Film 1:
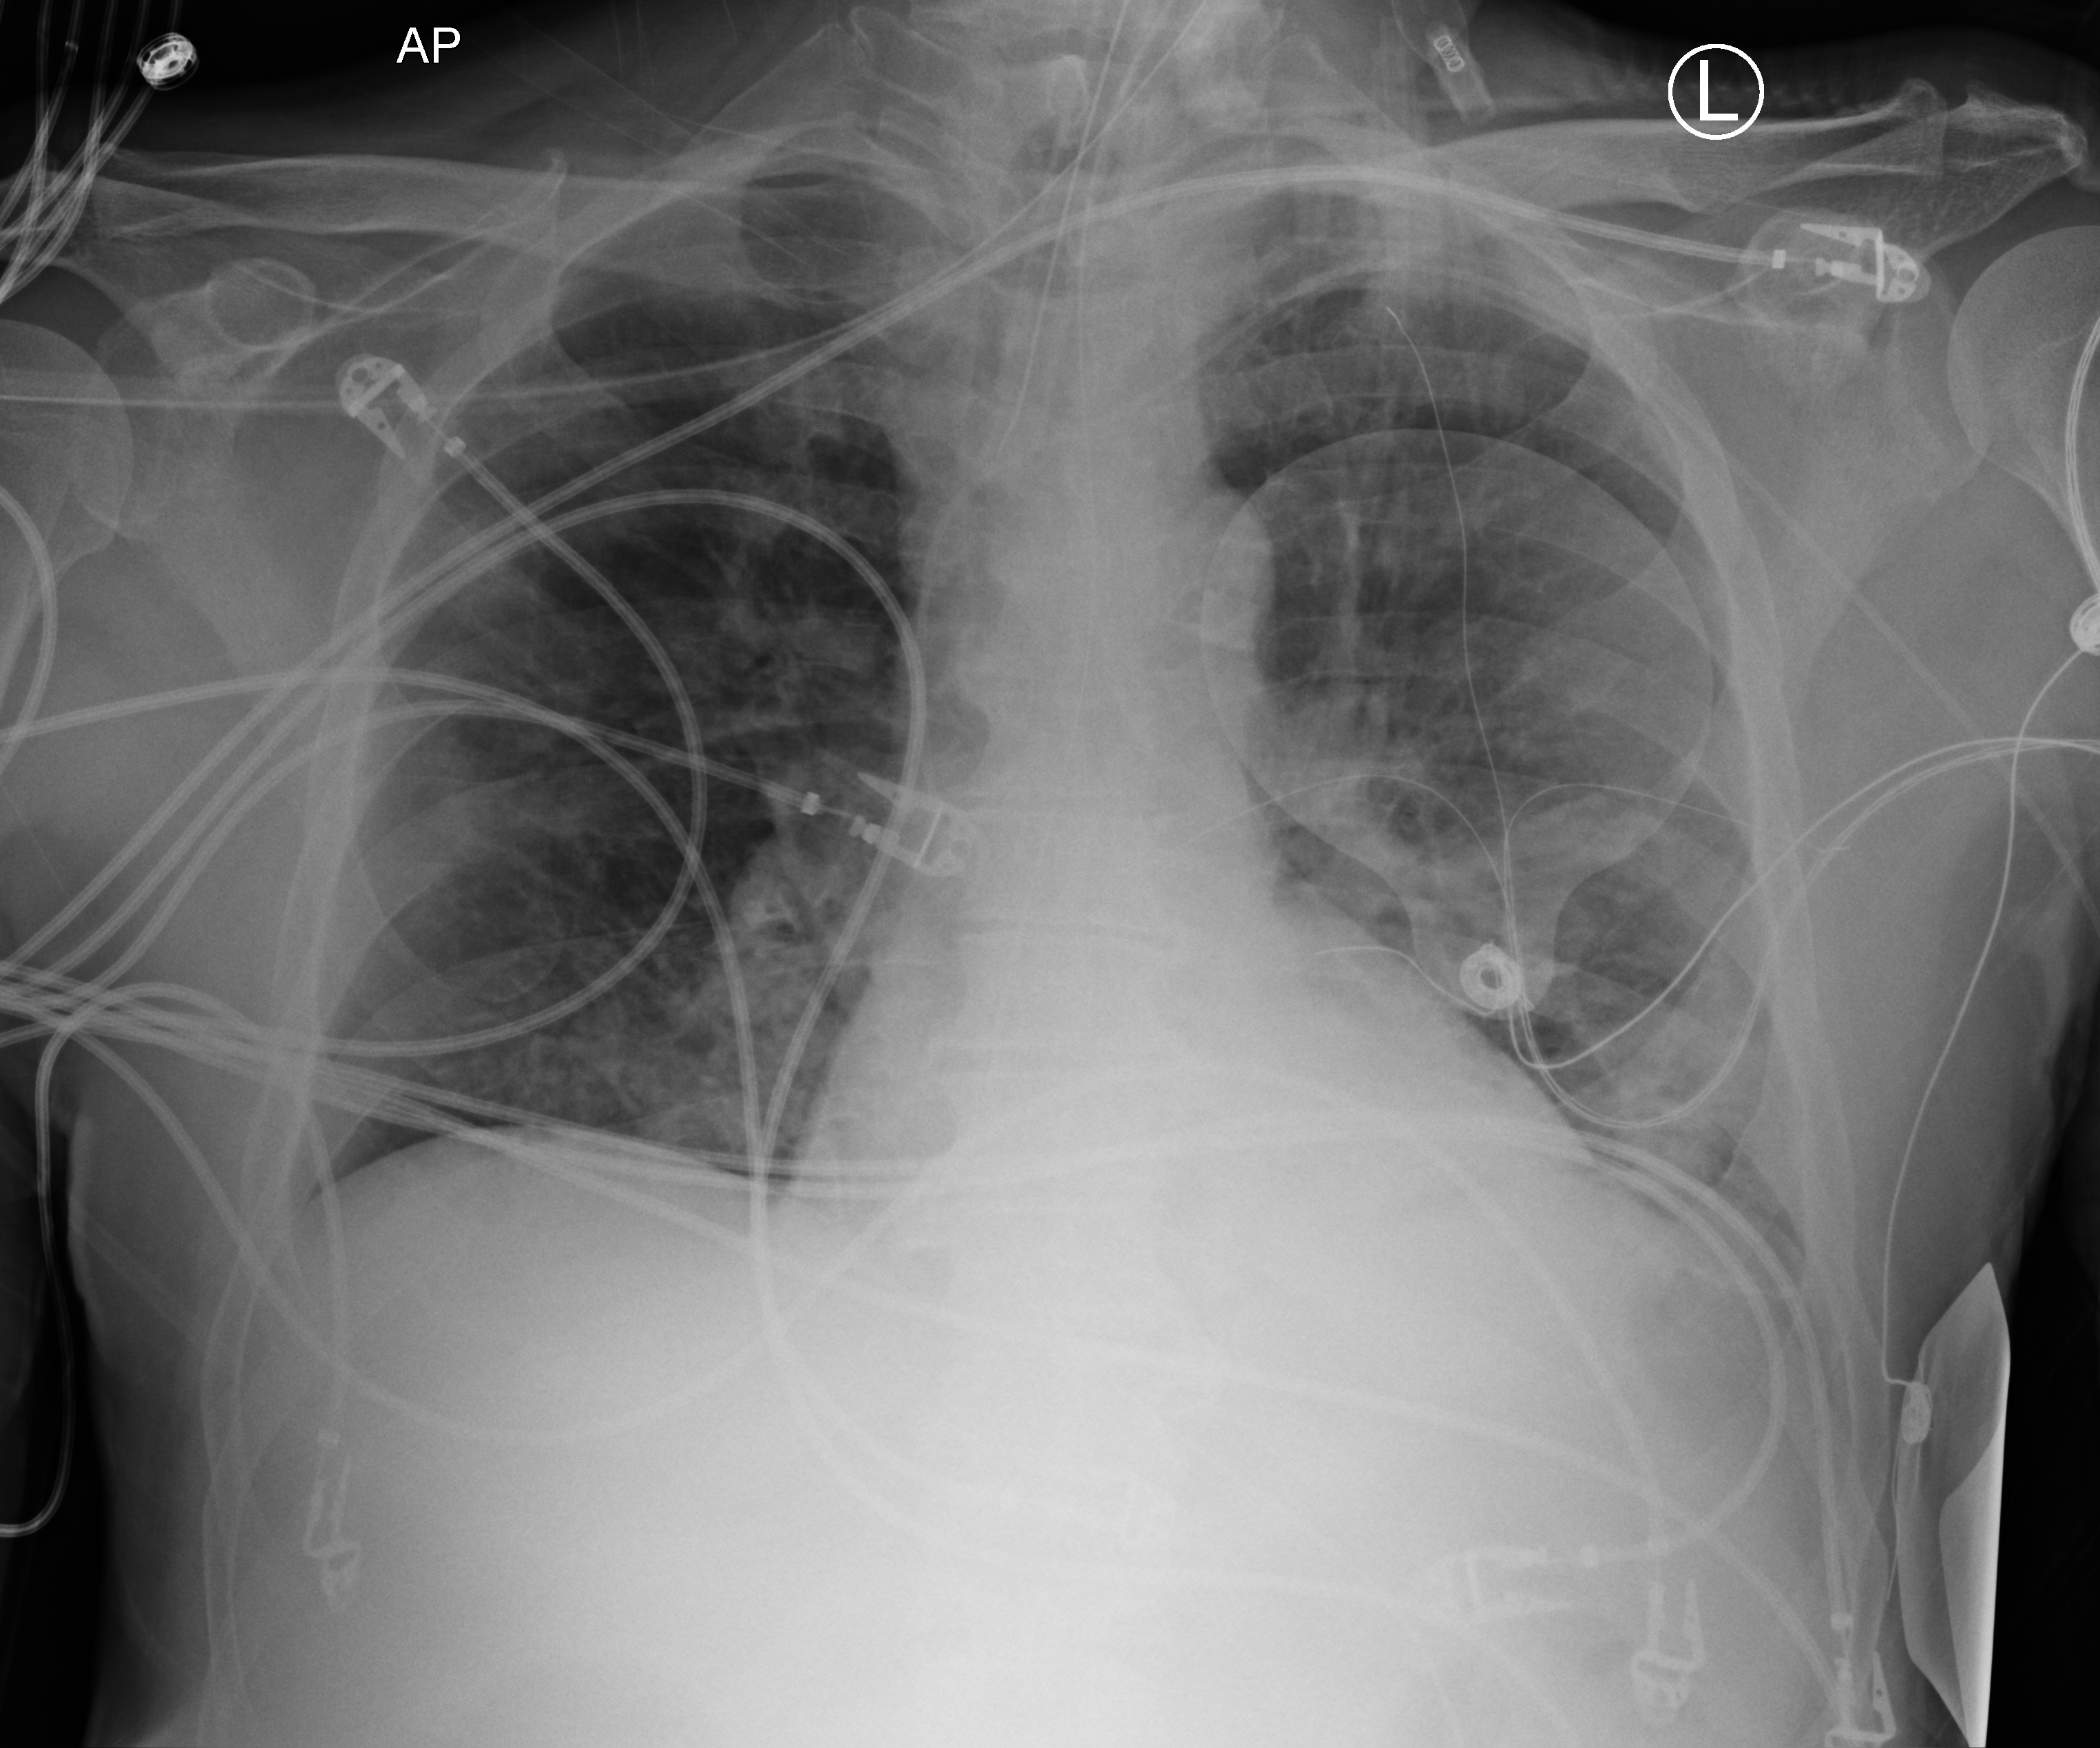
Chest X-ray, frontal view.
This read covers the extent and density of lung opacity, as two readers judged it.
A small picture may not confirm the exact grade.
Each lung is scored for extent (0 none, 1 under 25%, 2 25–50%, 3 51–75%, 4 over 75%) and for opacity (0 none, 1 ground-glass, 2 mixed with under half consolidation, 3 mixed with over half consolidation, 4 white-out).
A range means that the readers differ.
Right lung extent 2–3, opacity 2; left lung extent 2, opacity 2. Mean totals: extent 4.5 of 8, opacity 4 of 8.
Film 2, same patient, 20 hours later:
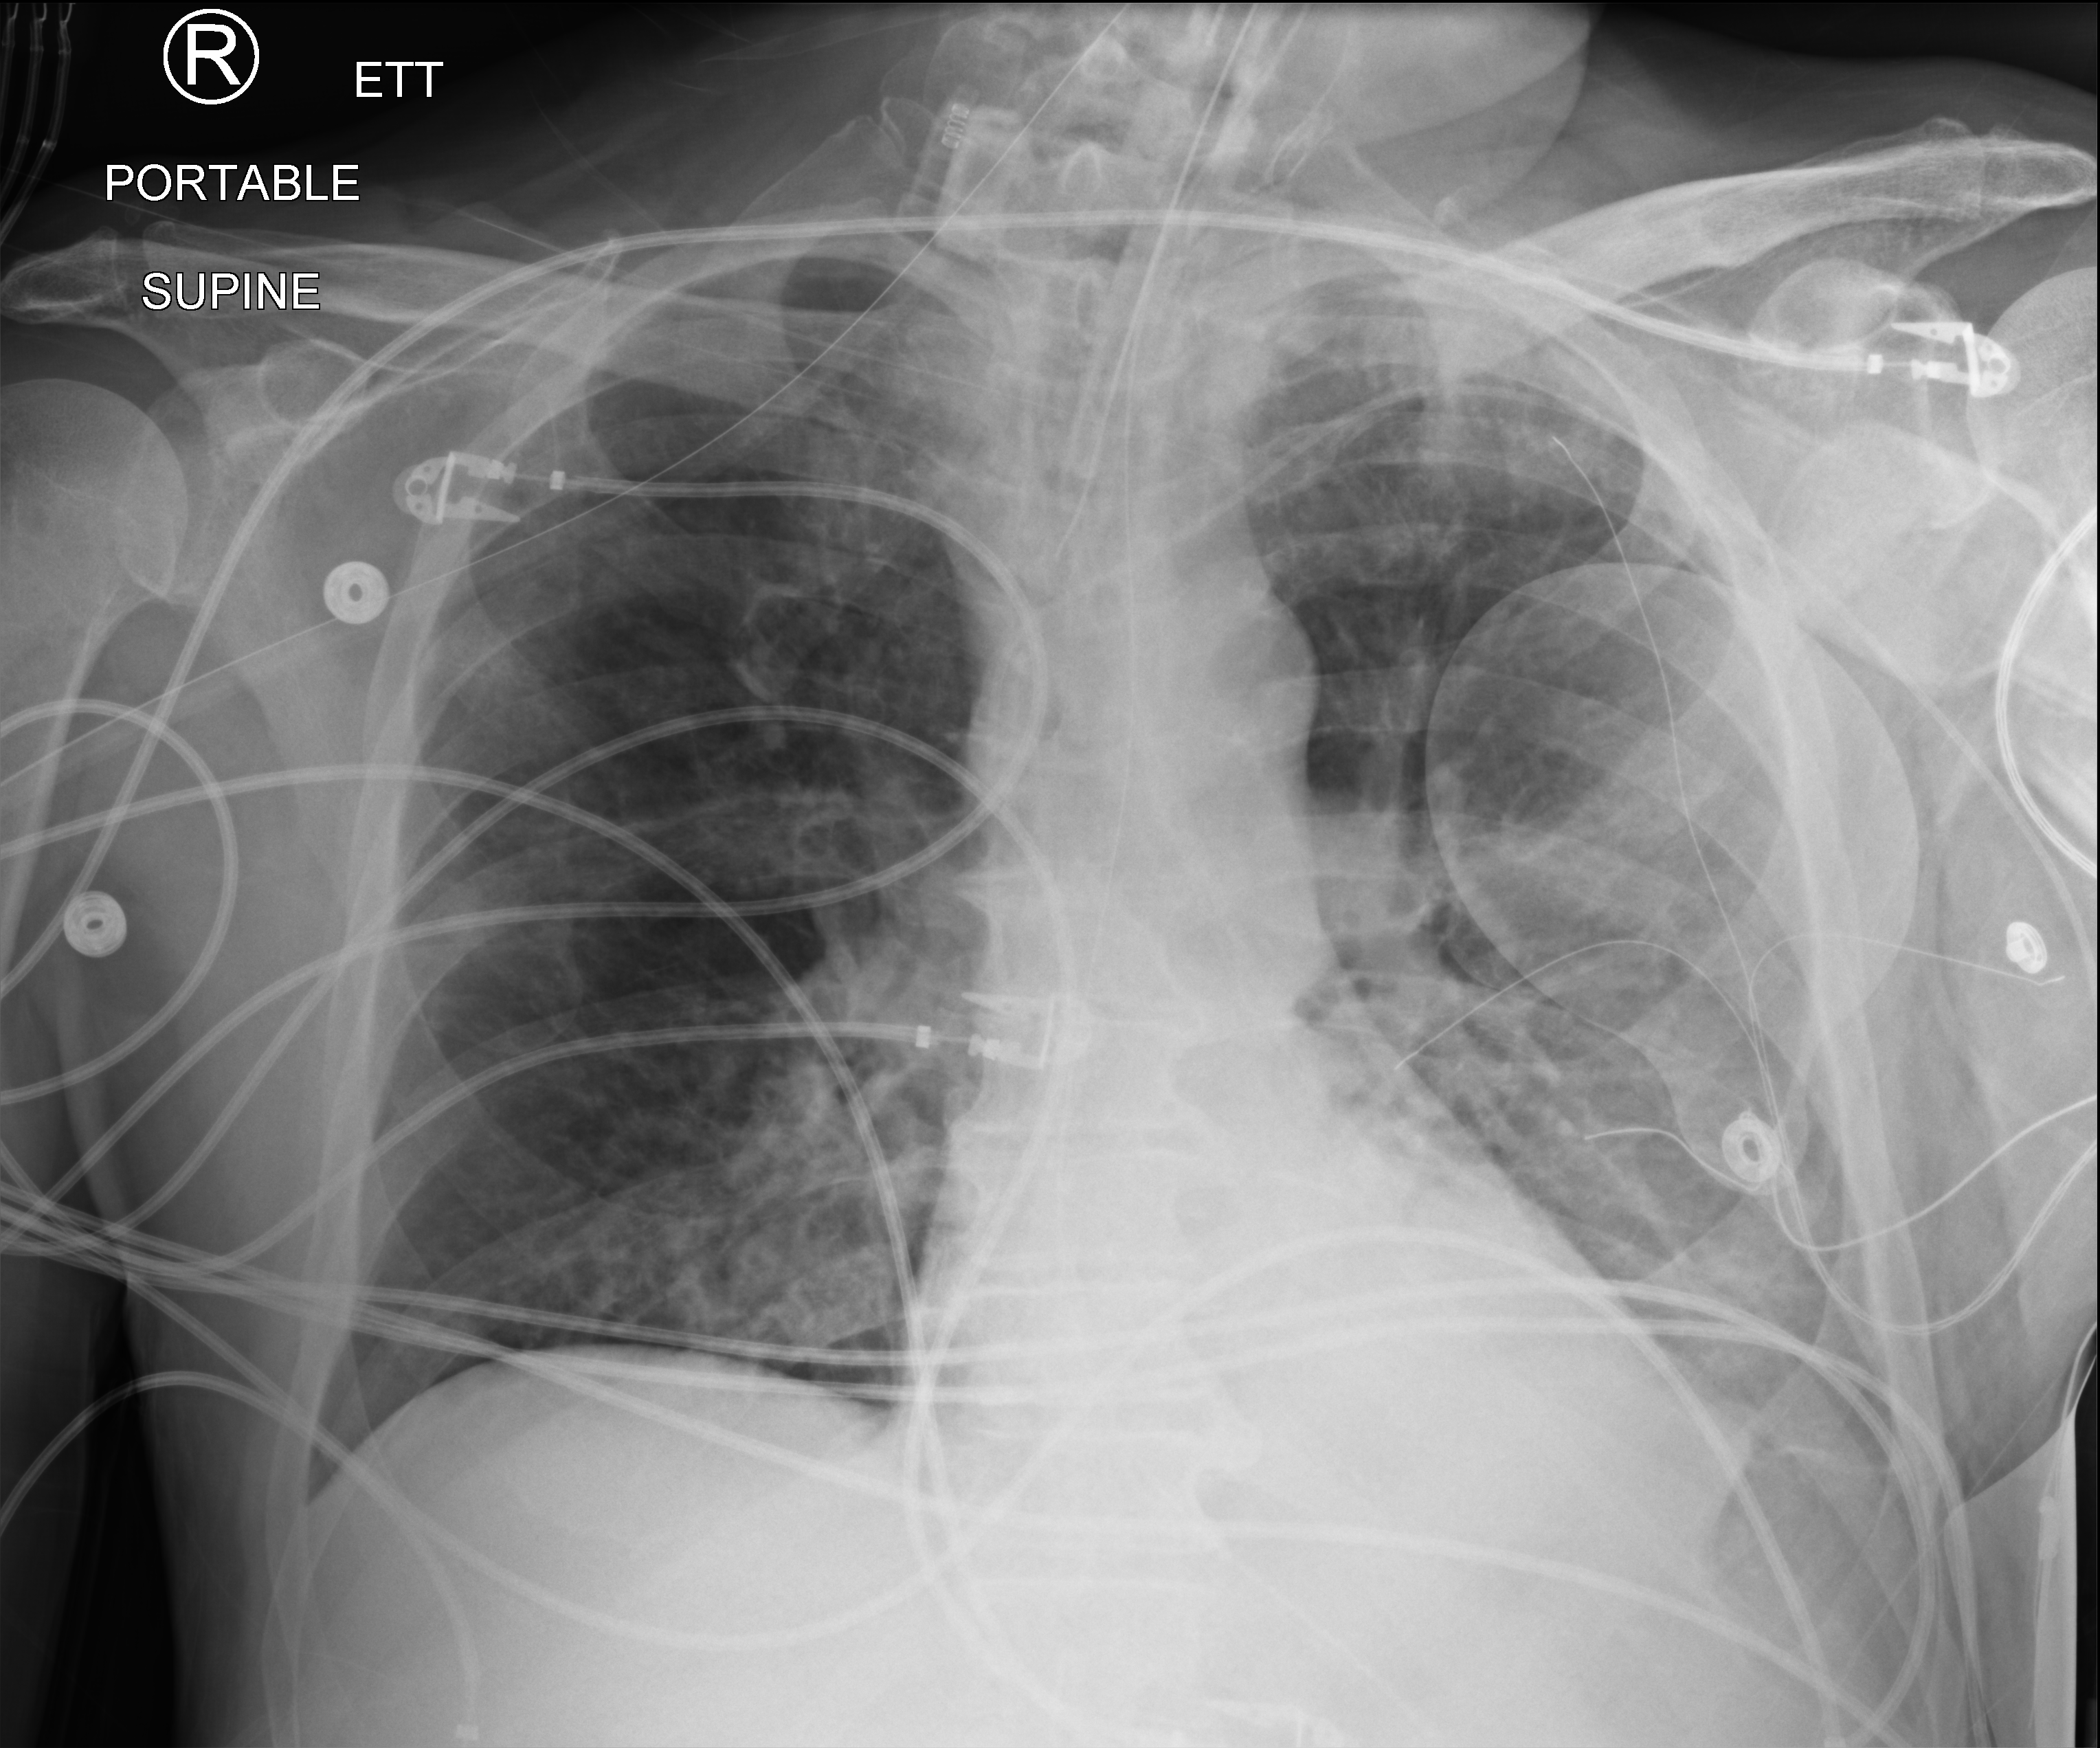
Right lung extent 2–3, opacity 2; left lung extent 4, opacity 2. Mean totals: extent 6.5 of 8, opacity 4 of 8.
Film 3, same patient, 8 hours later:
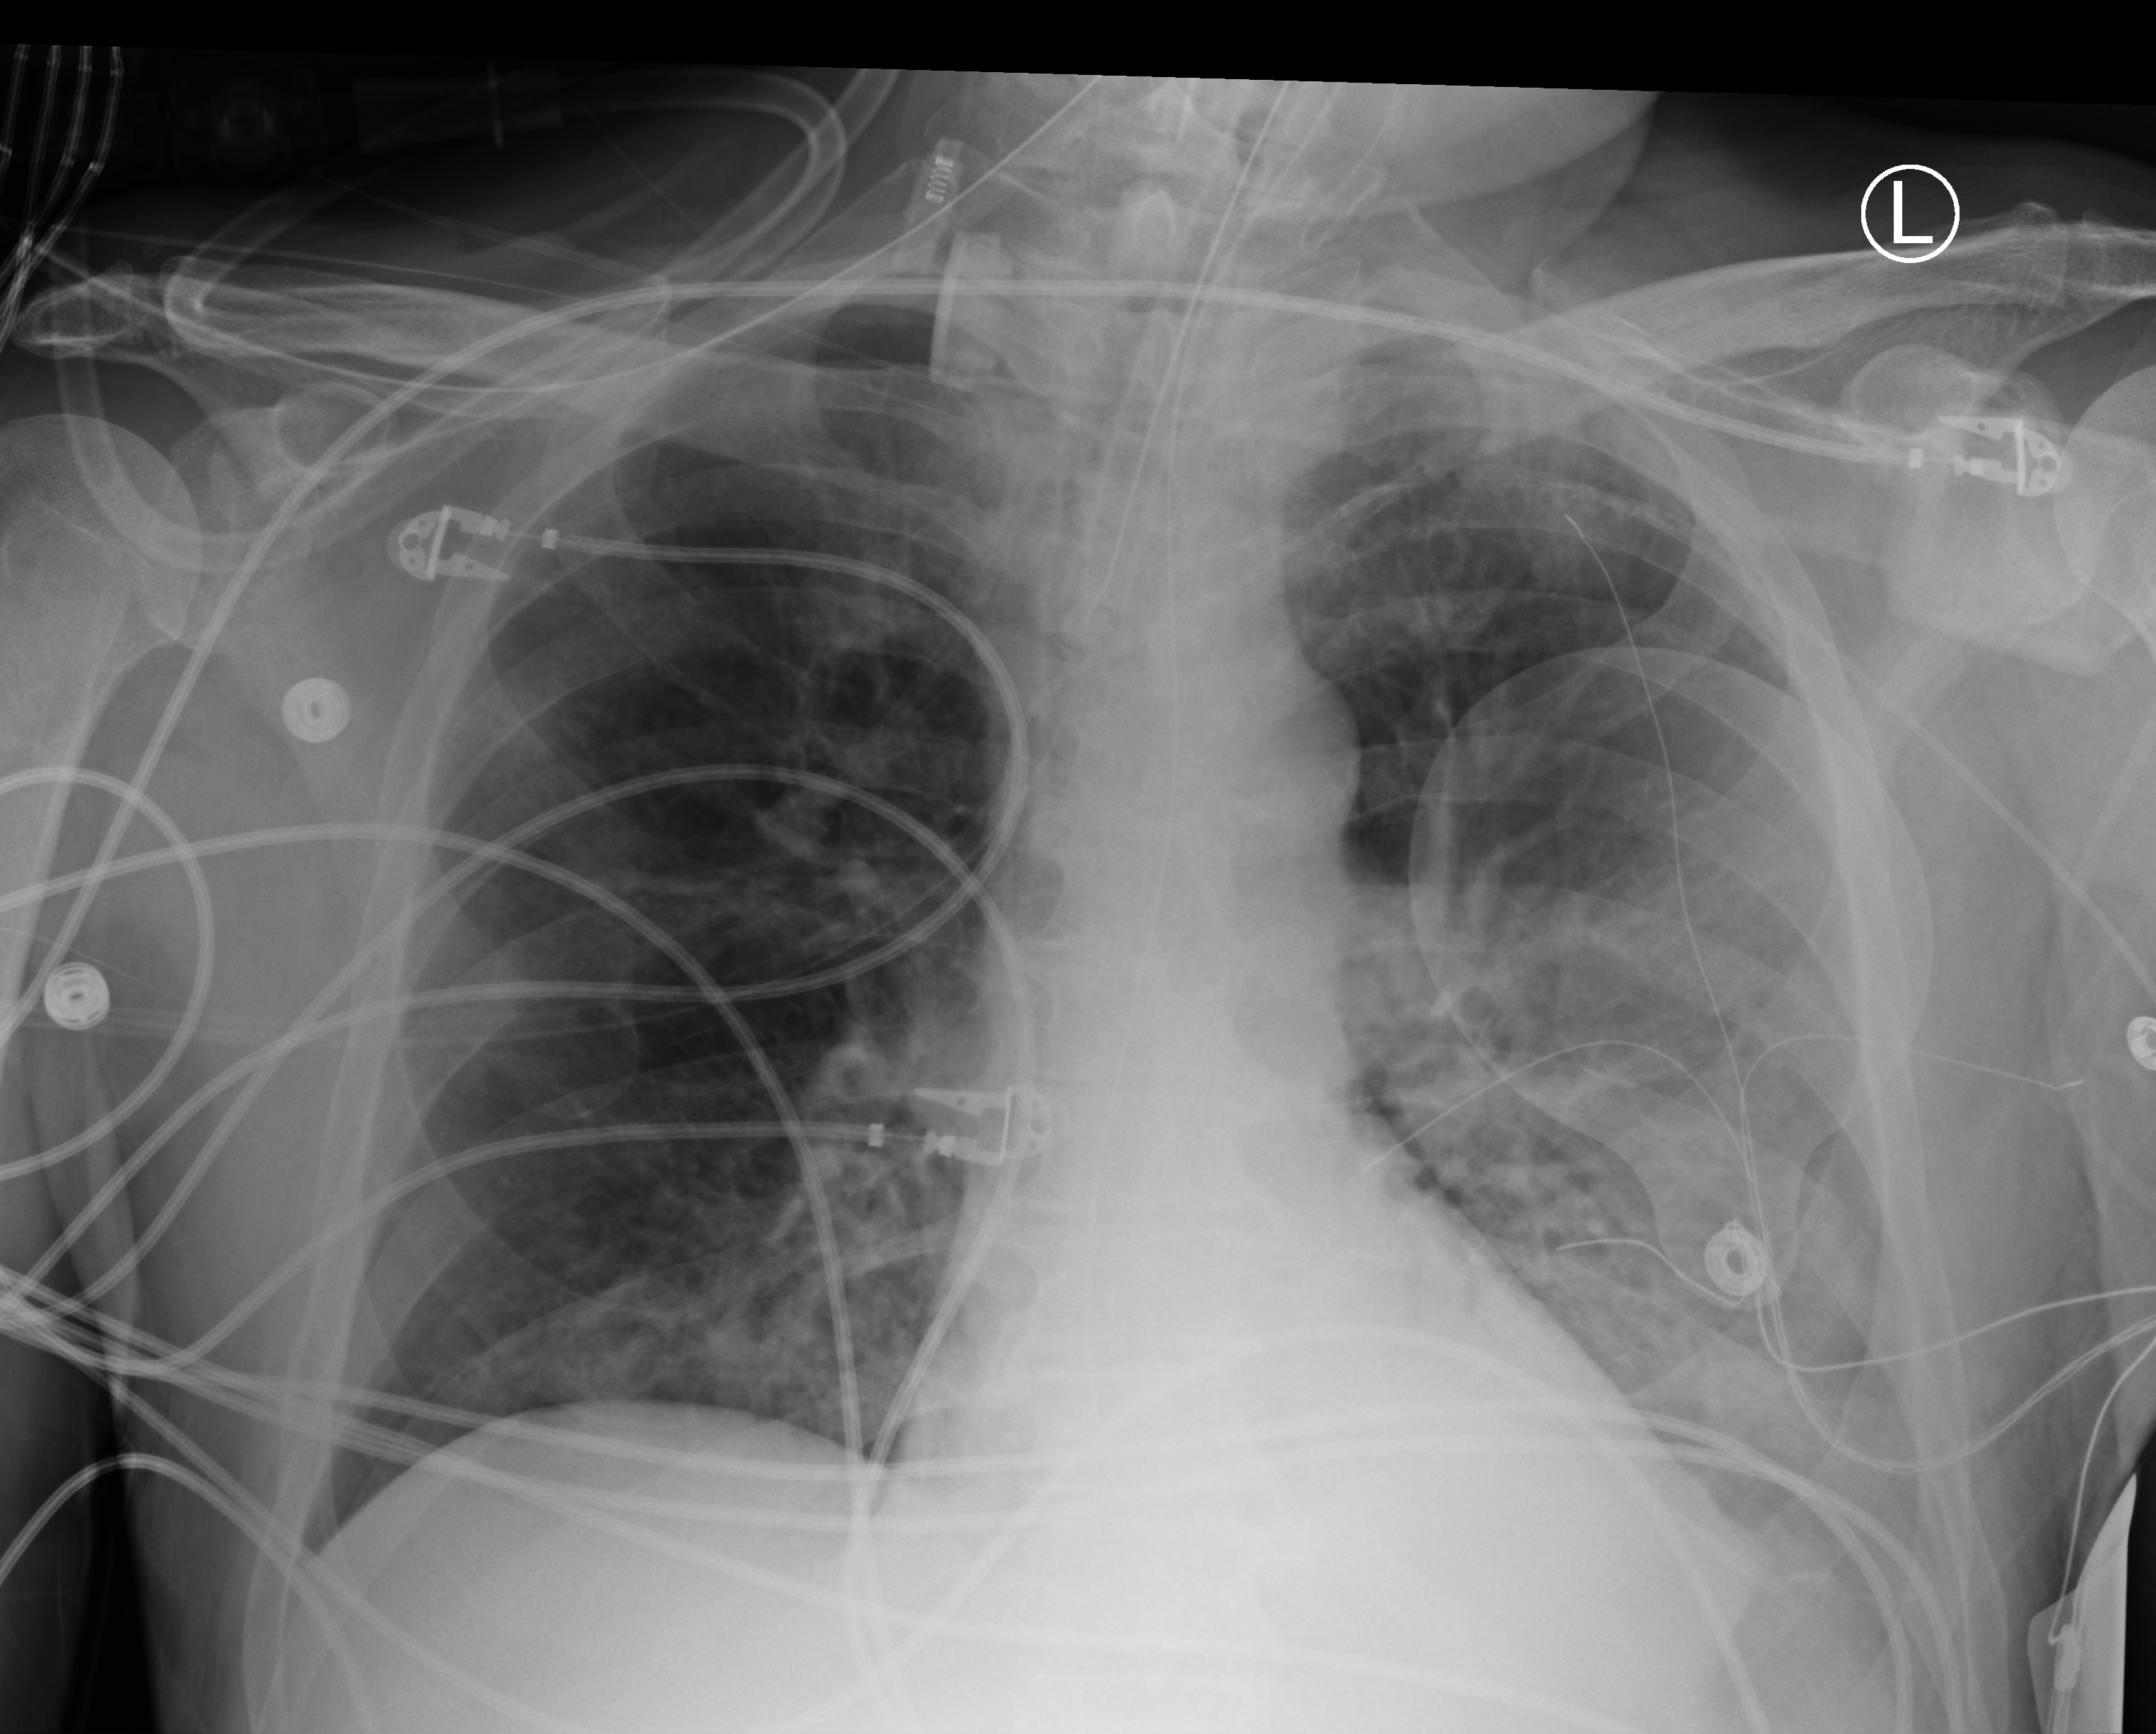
Right lung extent 2–3, opacity 2; left lung extent 4, opacity 2. Mean totals: extent 6.5 of 8, opacity 4 of 8.
Mean total extent rose from 4.5 of 8 on the first film to 6.5 on the last.